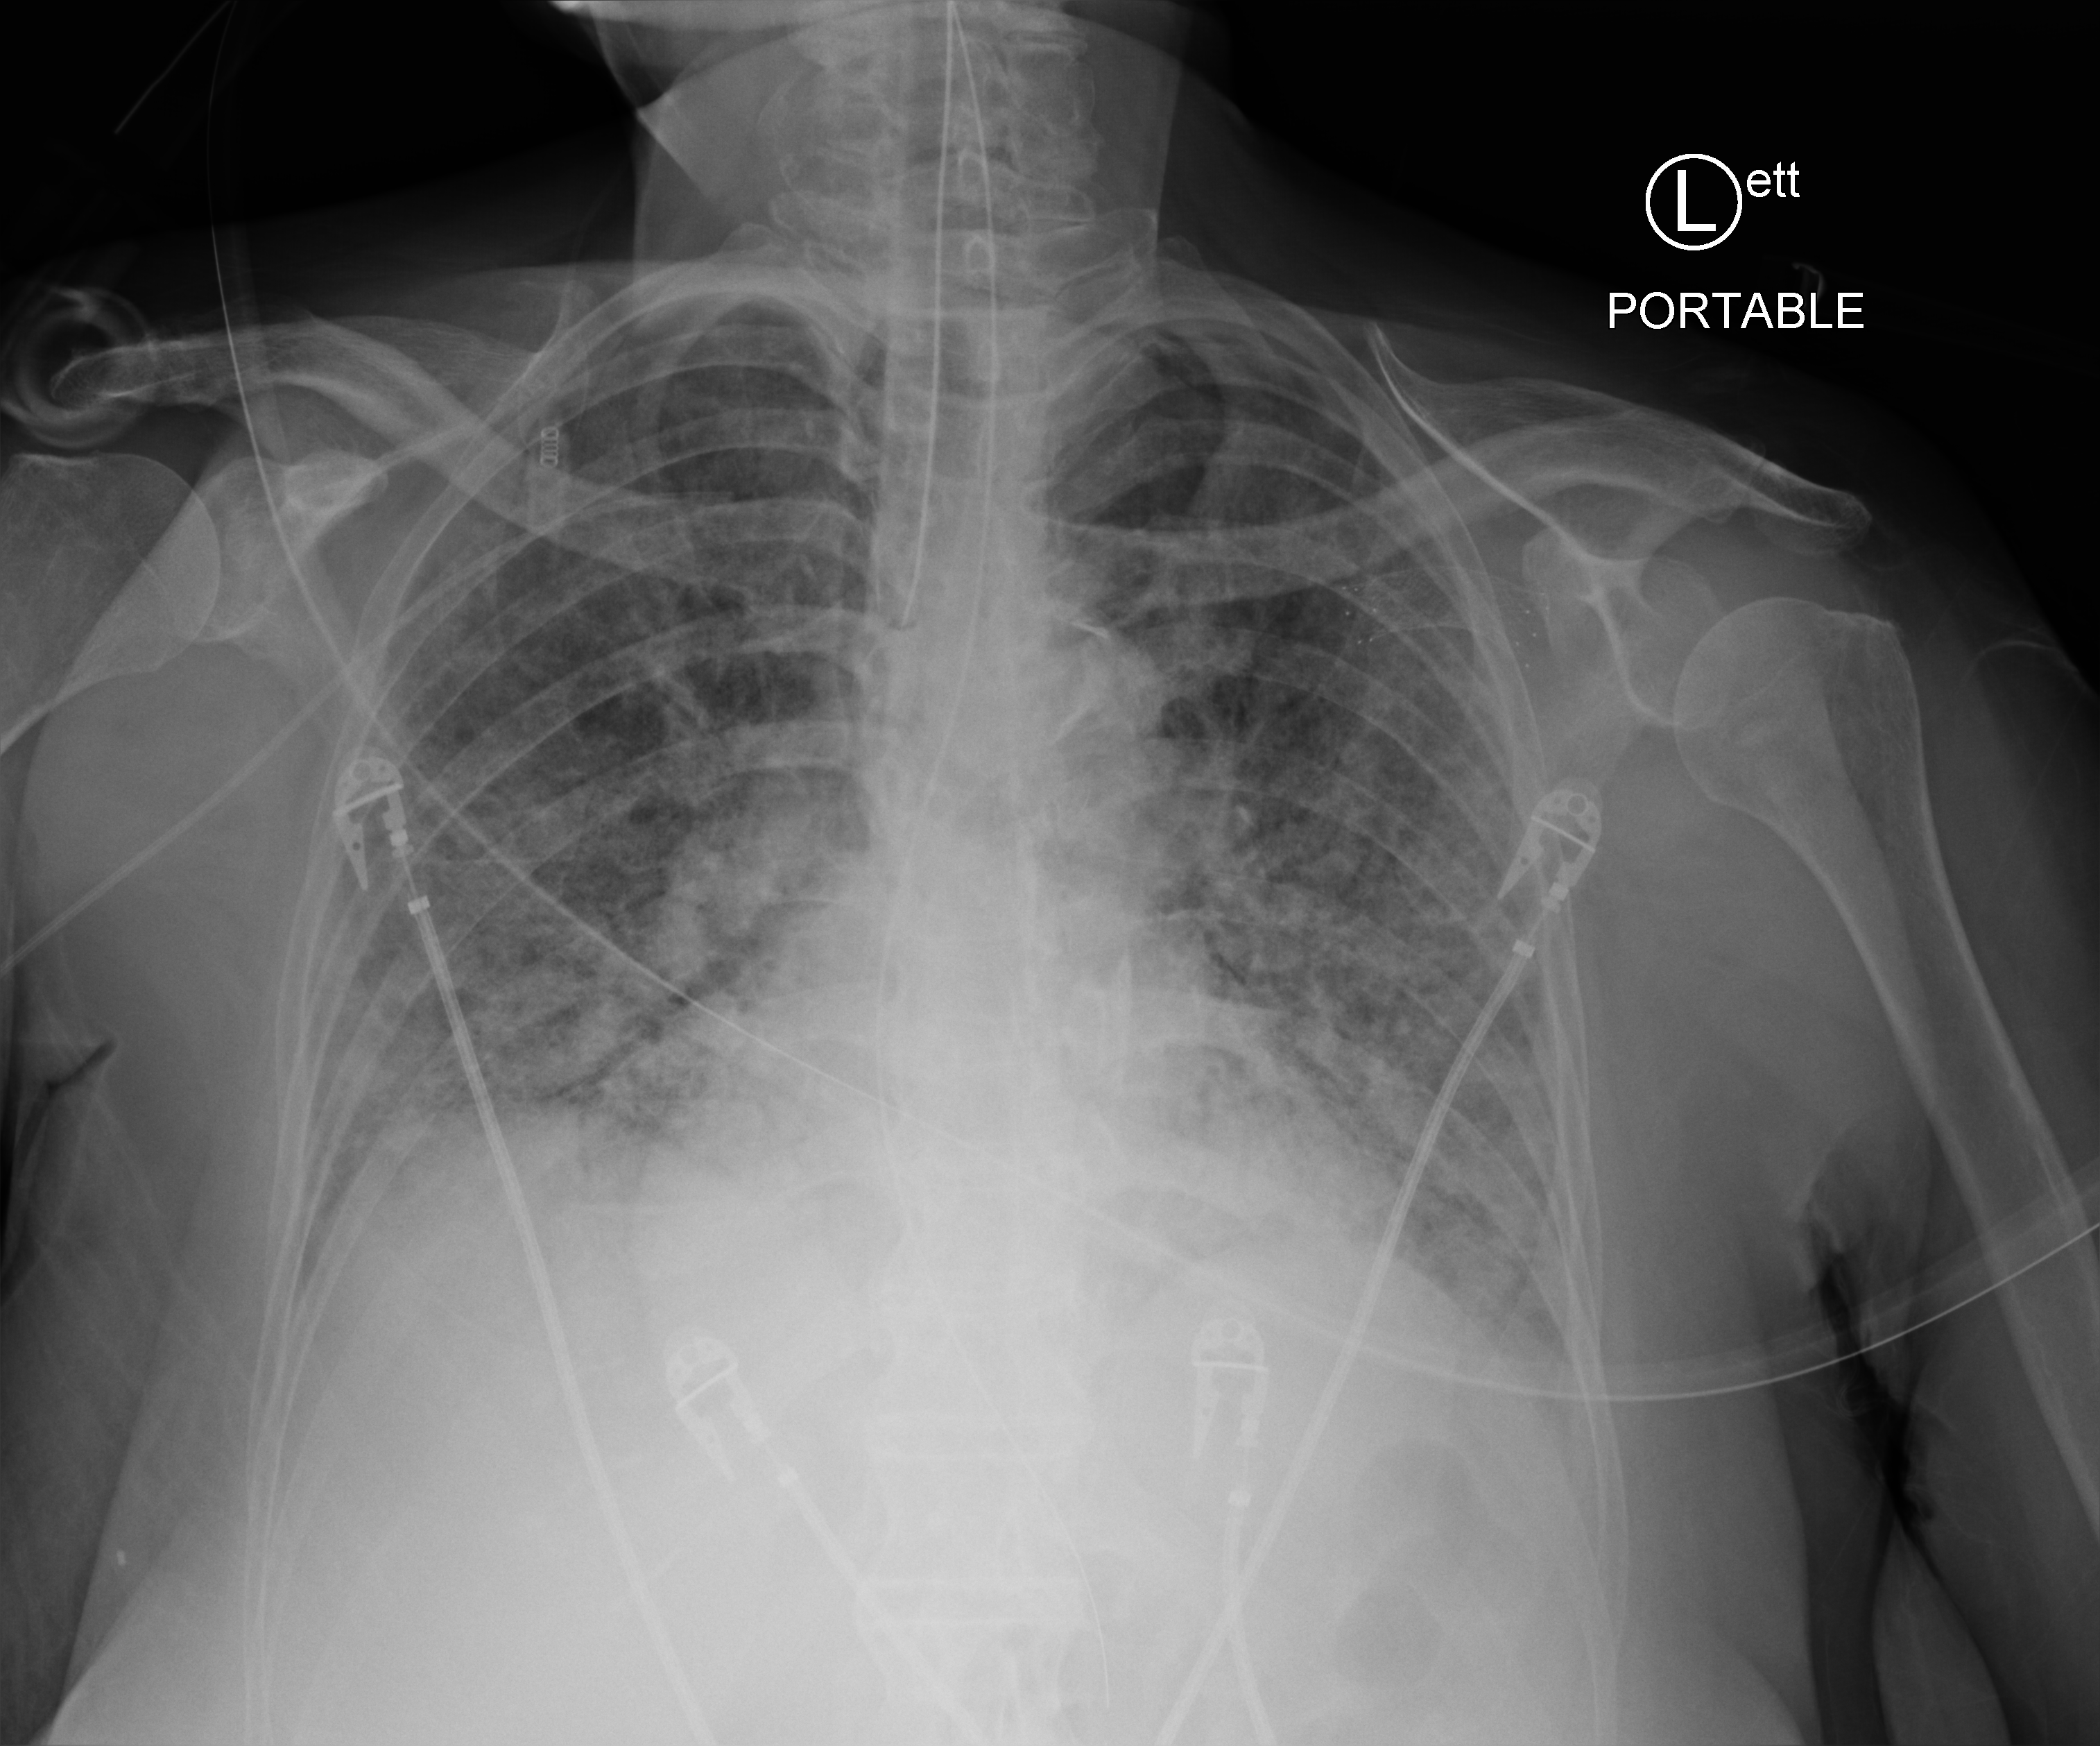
Frontal chest radiograph.
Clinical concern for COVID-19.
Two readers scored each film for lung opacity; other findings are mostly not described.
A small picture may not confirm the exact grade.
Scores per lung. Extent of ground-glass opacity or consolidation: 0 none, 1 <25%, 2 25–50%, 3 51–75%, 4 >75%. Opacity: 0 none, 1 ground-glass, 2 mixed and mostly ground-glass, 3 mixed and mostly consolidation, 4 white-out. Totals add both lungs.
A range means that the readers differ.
Right lung extent 4, opacity 3; left lung extent 4, opacity 3. Mean totals: extent 8 of 8, opacity 6 of 8.